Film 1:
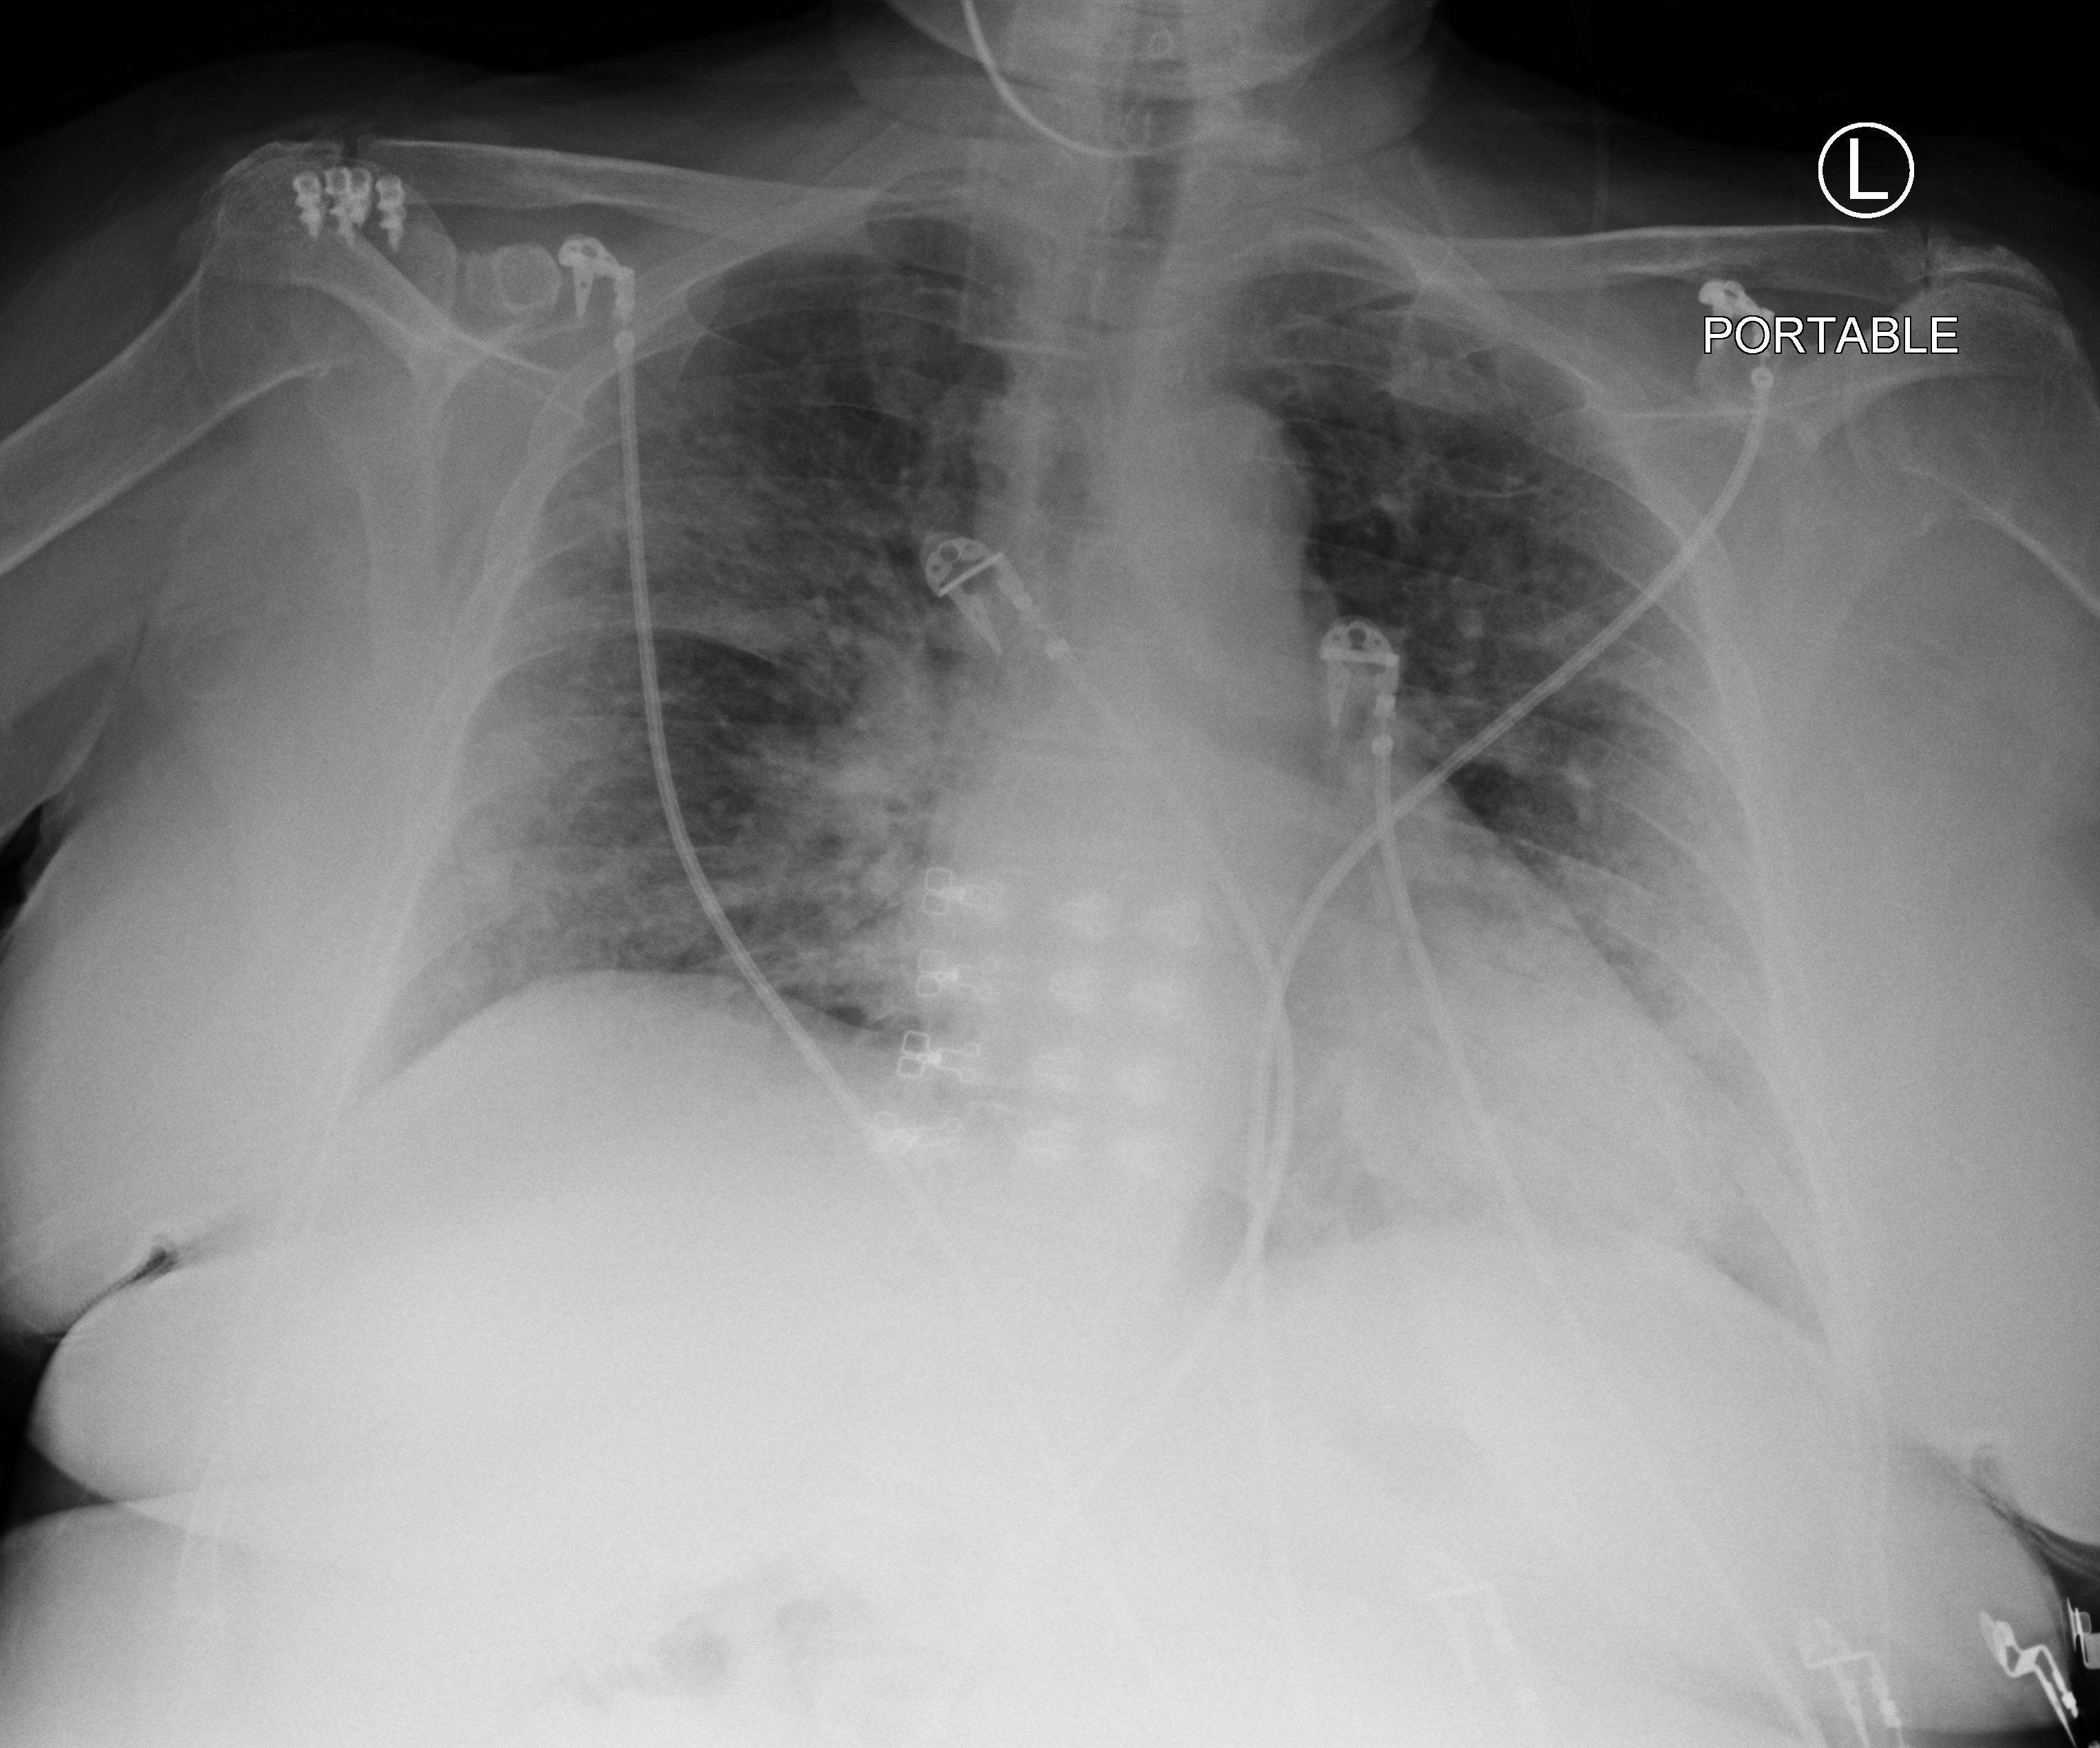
Frontal chest film.
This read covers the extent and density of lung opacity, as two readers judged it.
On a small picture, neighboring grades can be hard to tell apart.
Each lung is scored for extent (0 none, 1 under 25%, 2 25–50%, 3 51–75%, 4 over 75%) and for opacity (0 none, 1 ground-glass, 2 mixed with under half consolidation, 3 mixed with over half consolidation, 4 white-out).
Reader 1: extent right 3, left 3 (total 6); opacity right 2, left 2 (total 4).
Reader 2: extent right 4, left 4 (total 8); opacity right 2, left 2 (total 4).
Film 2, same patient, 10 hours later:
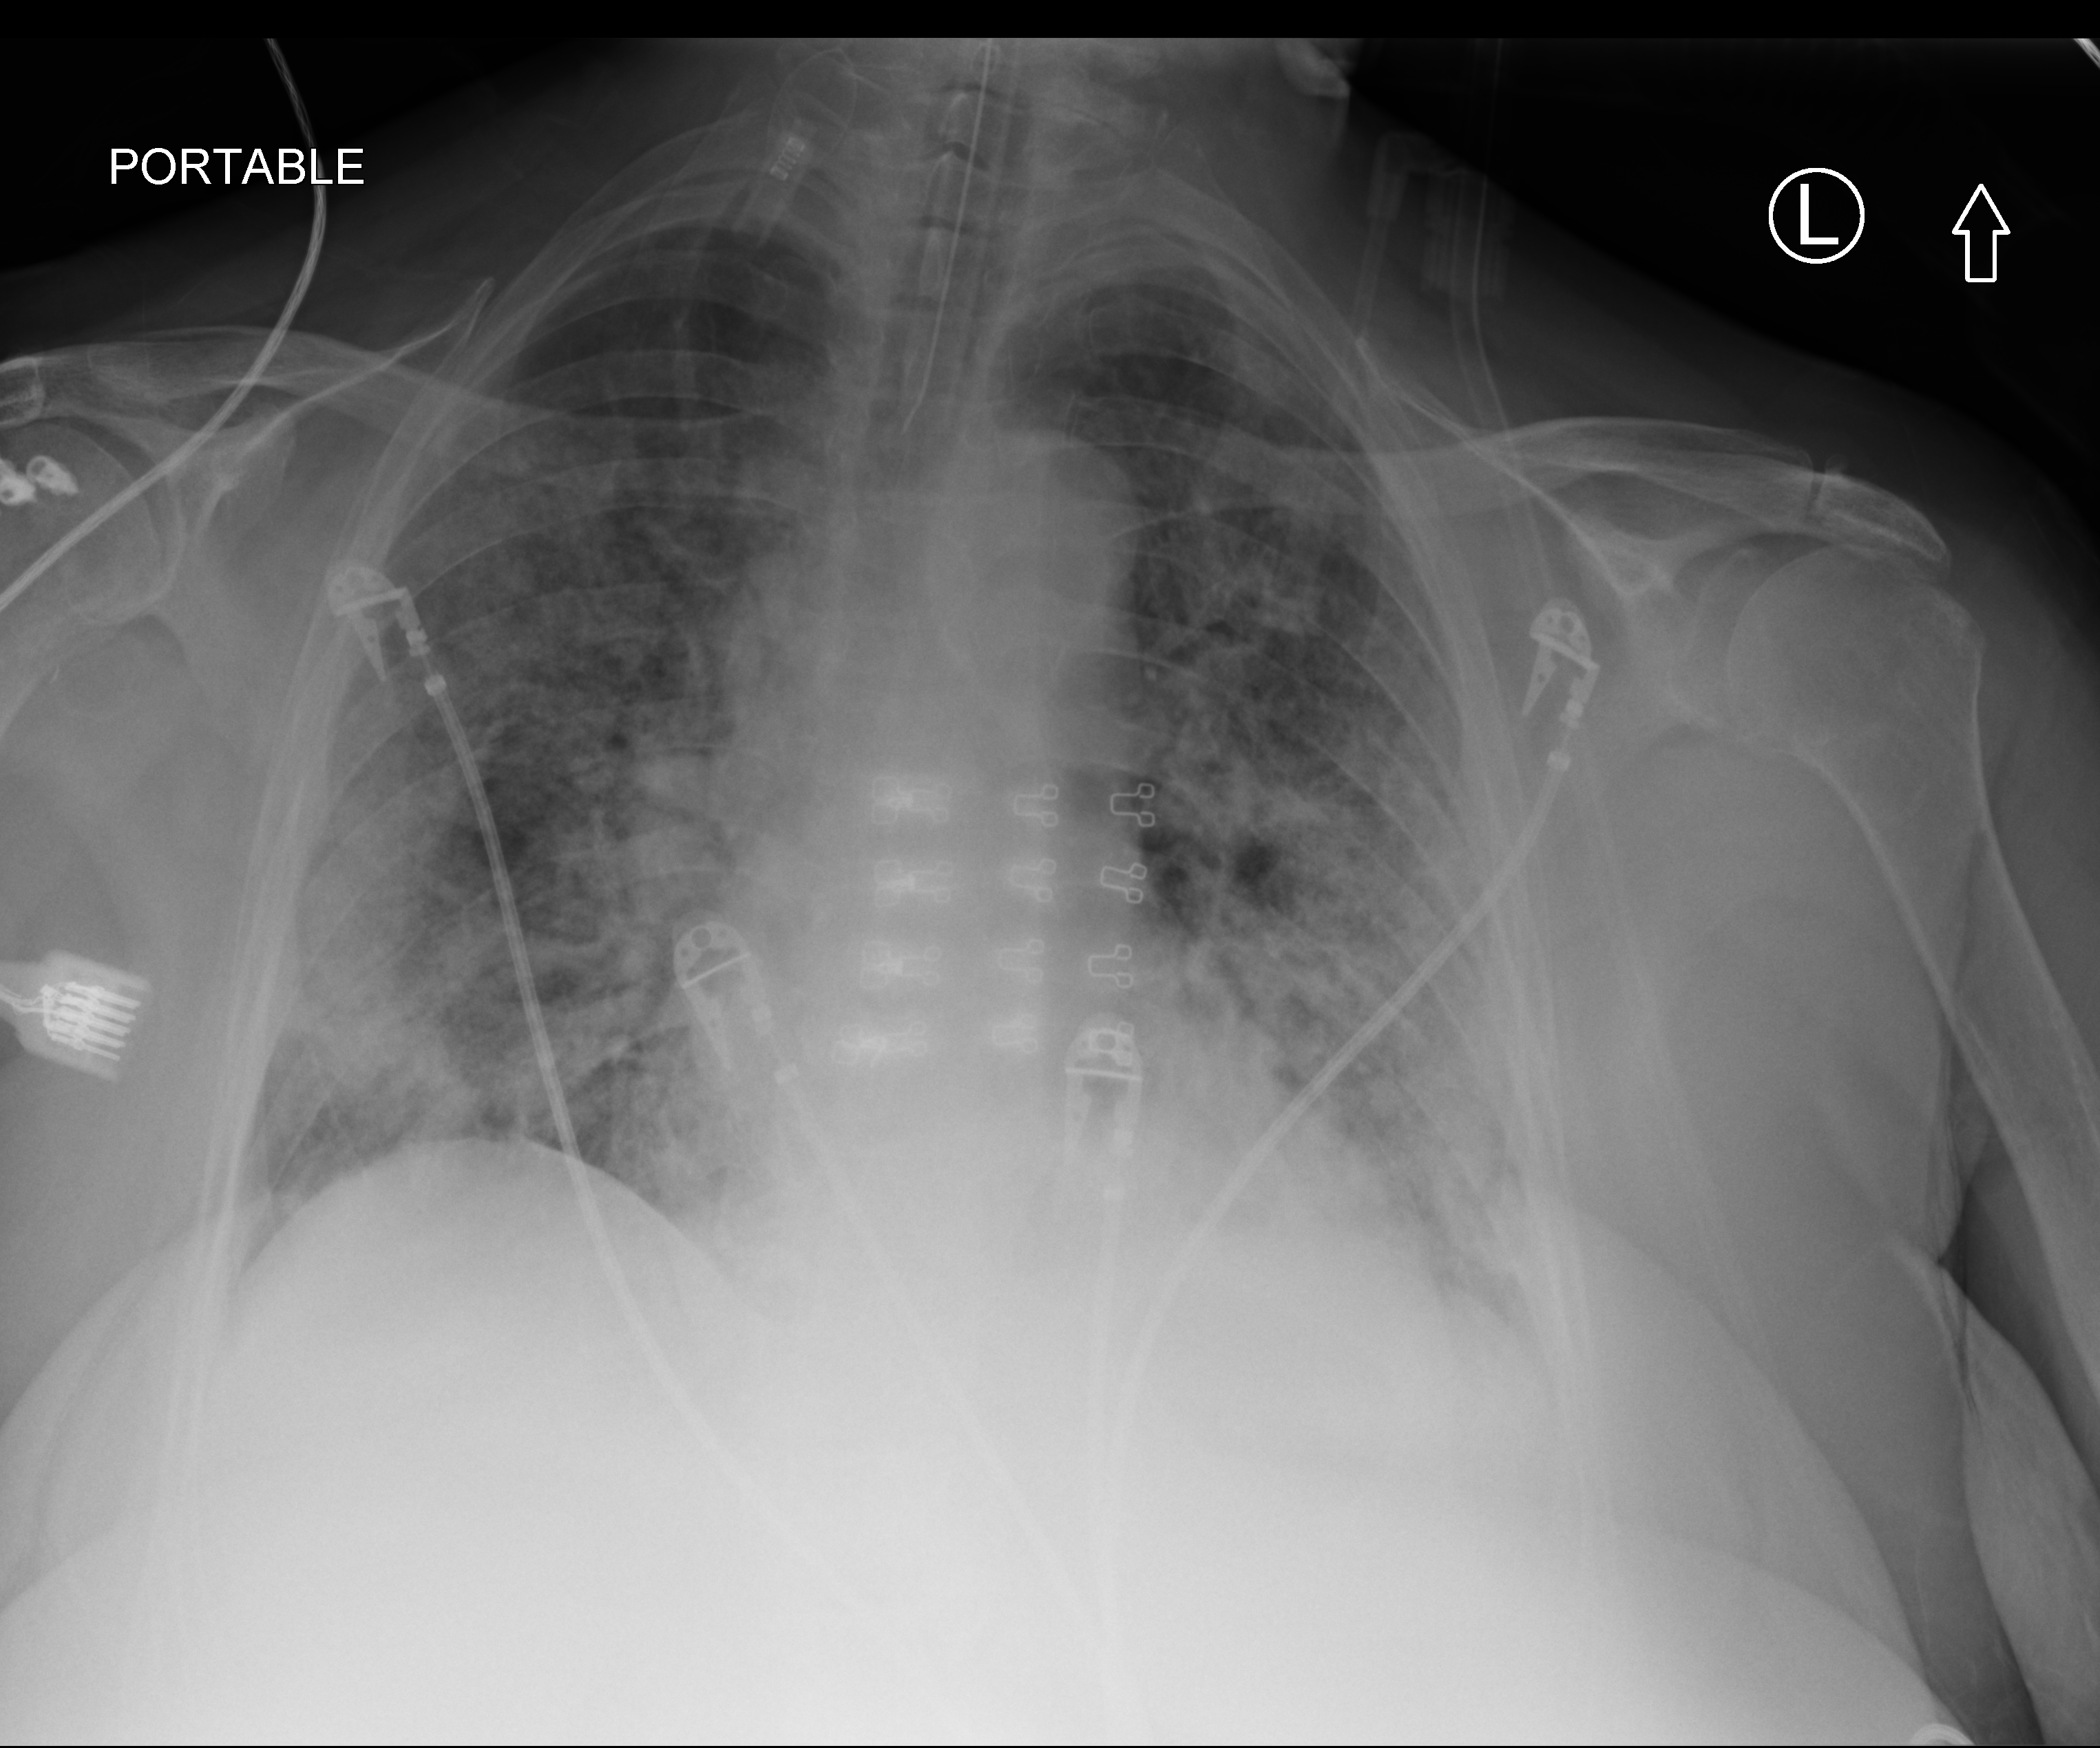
Reader 1: extent right 4, left 4 (total 8); opacity right 2, left 2 (total 4).
Reader 2: extent right 3, left 4 (total 7); opacity right 2, left 2 (total 4).
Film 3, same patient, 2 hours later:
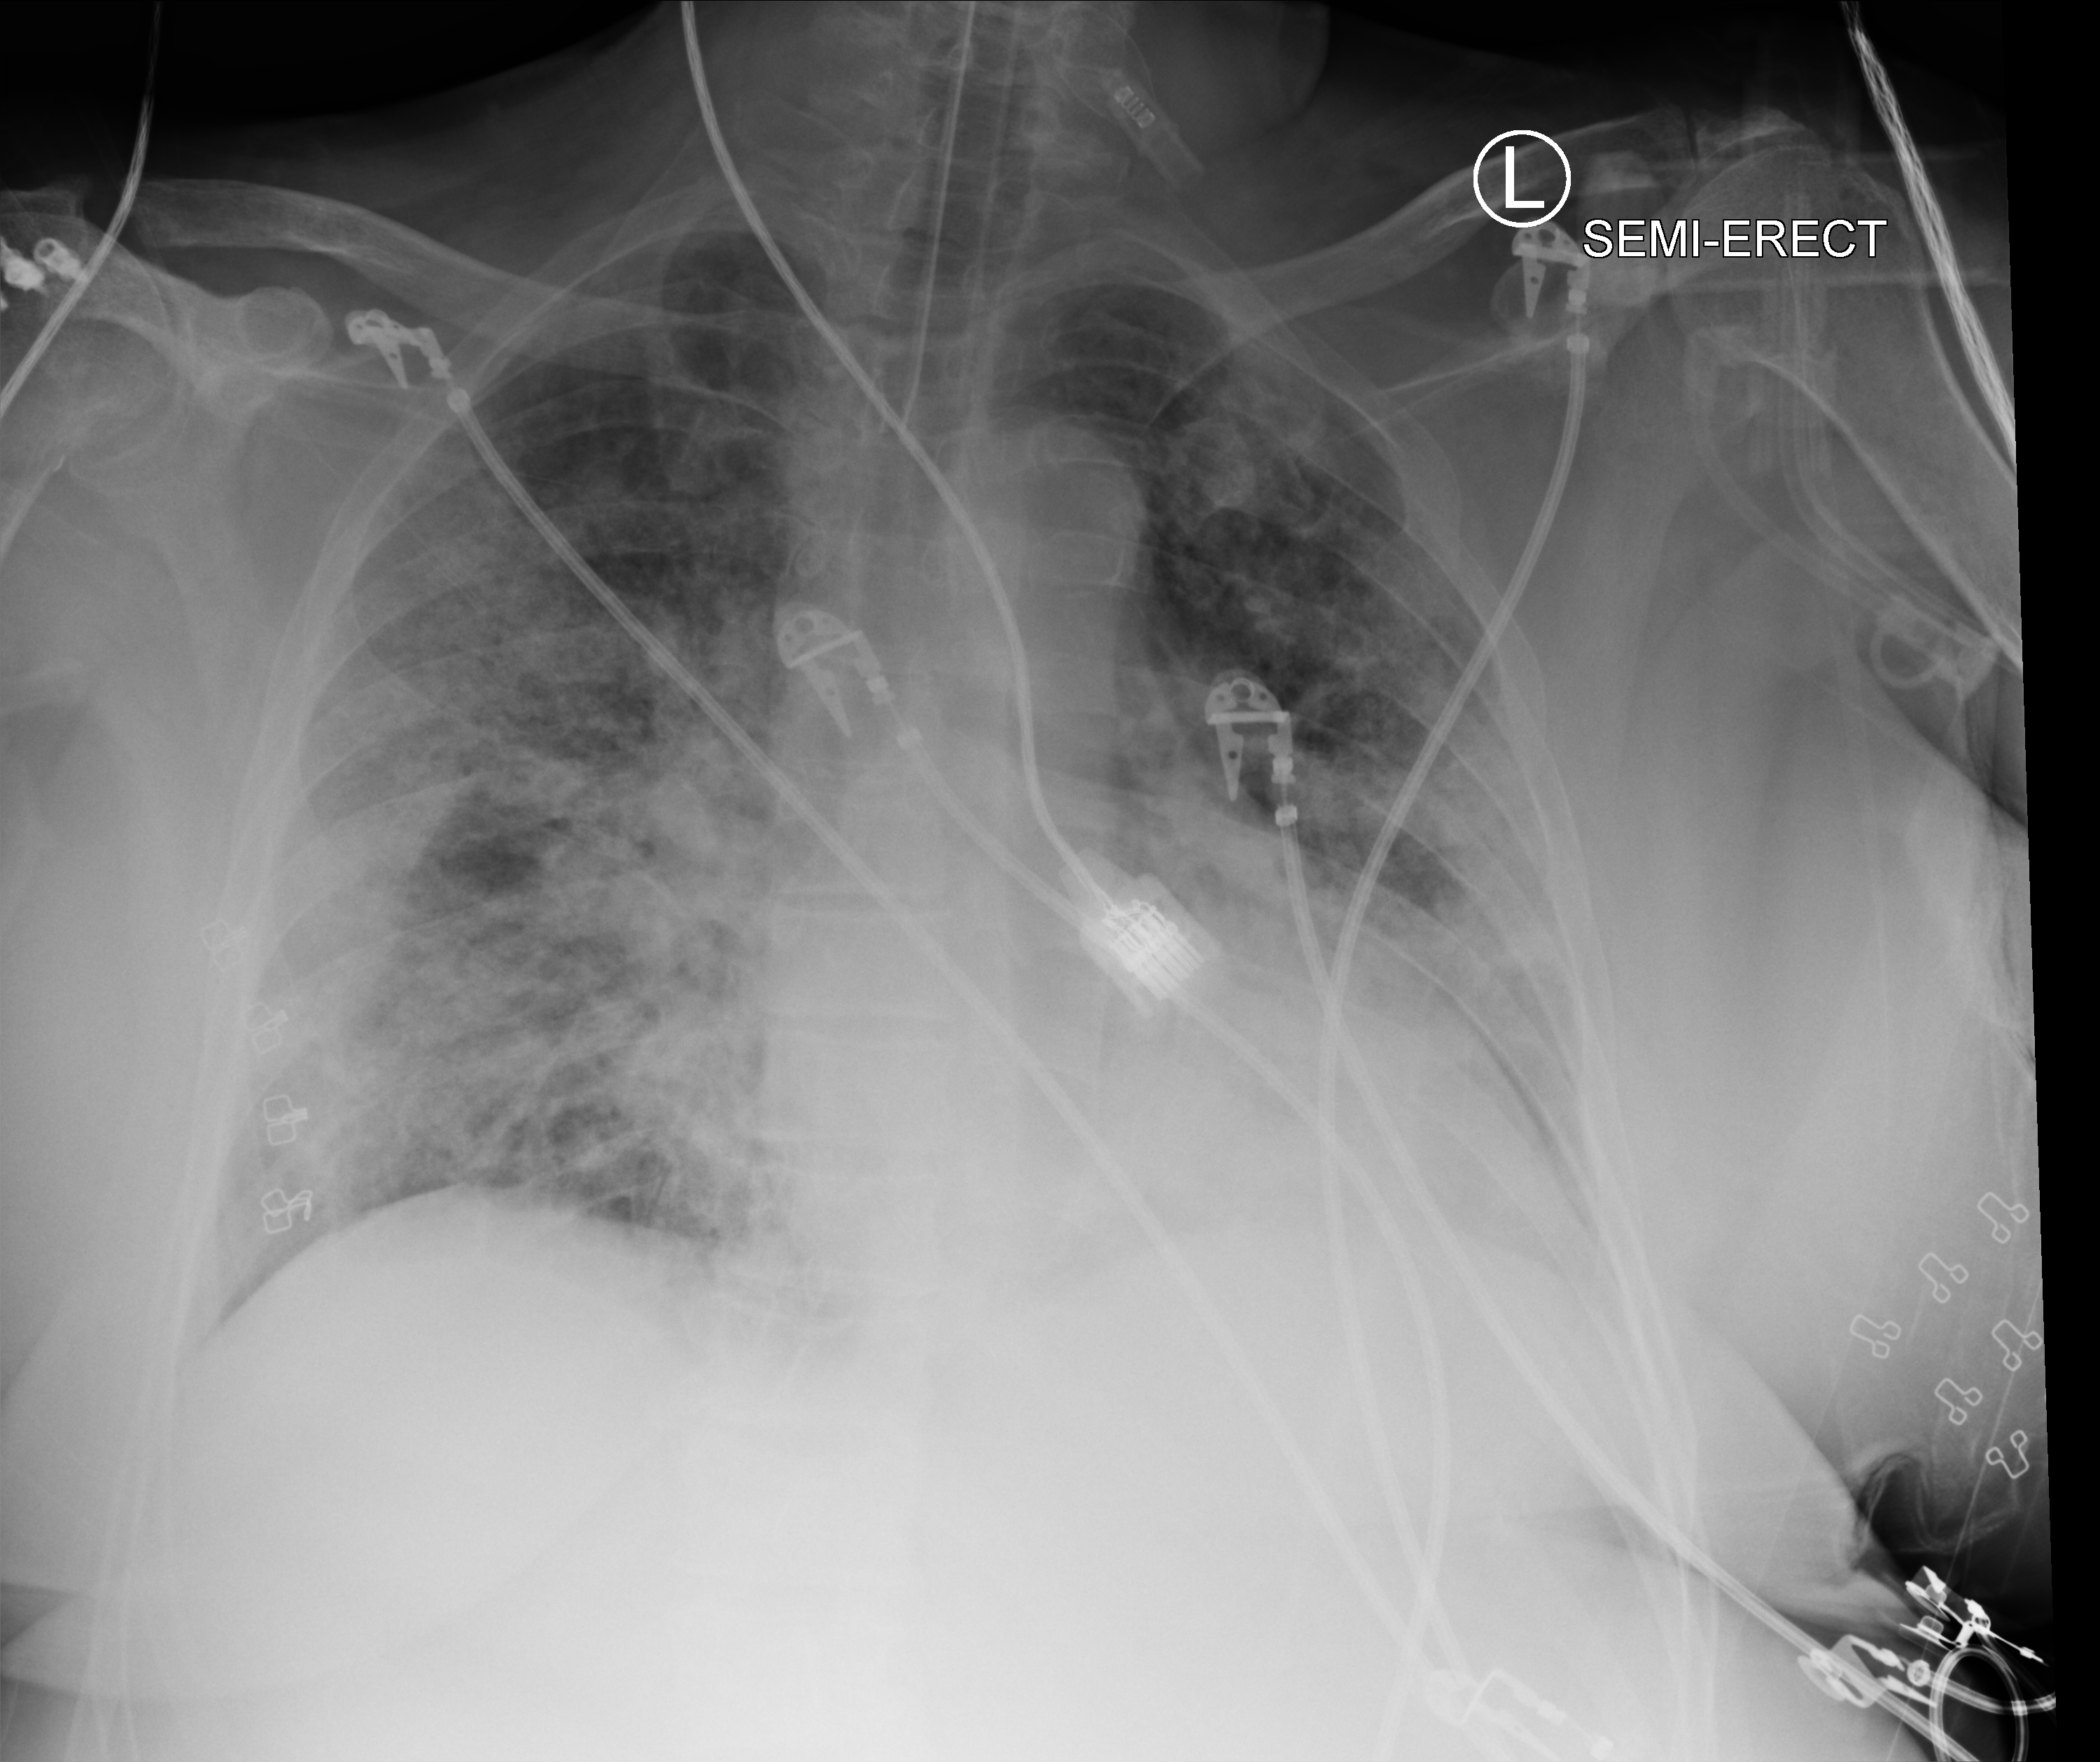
Reader 1: extent right 4, left 3 (total 7); opacity right 2, left 2 (total 4).
Reader 2: extent right 4, left 4 (total 8); opacity right 2, left 2 (total 4).
Mean total extent rose from 7 of 8 on the first film to 7.5 on the last.